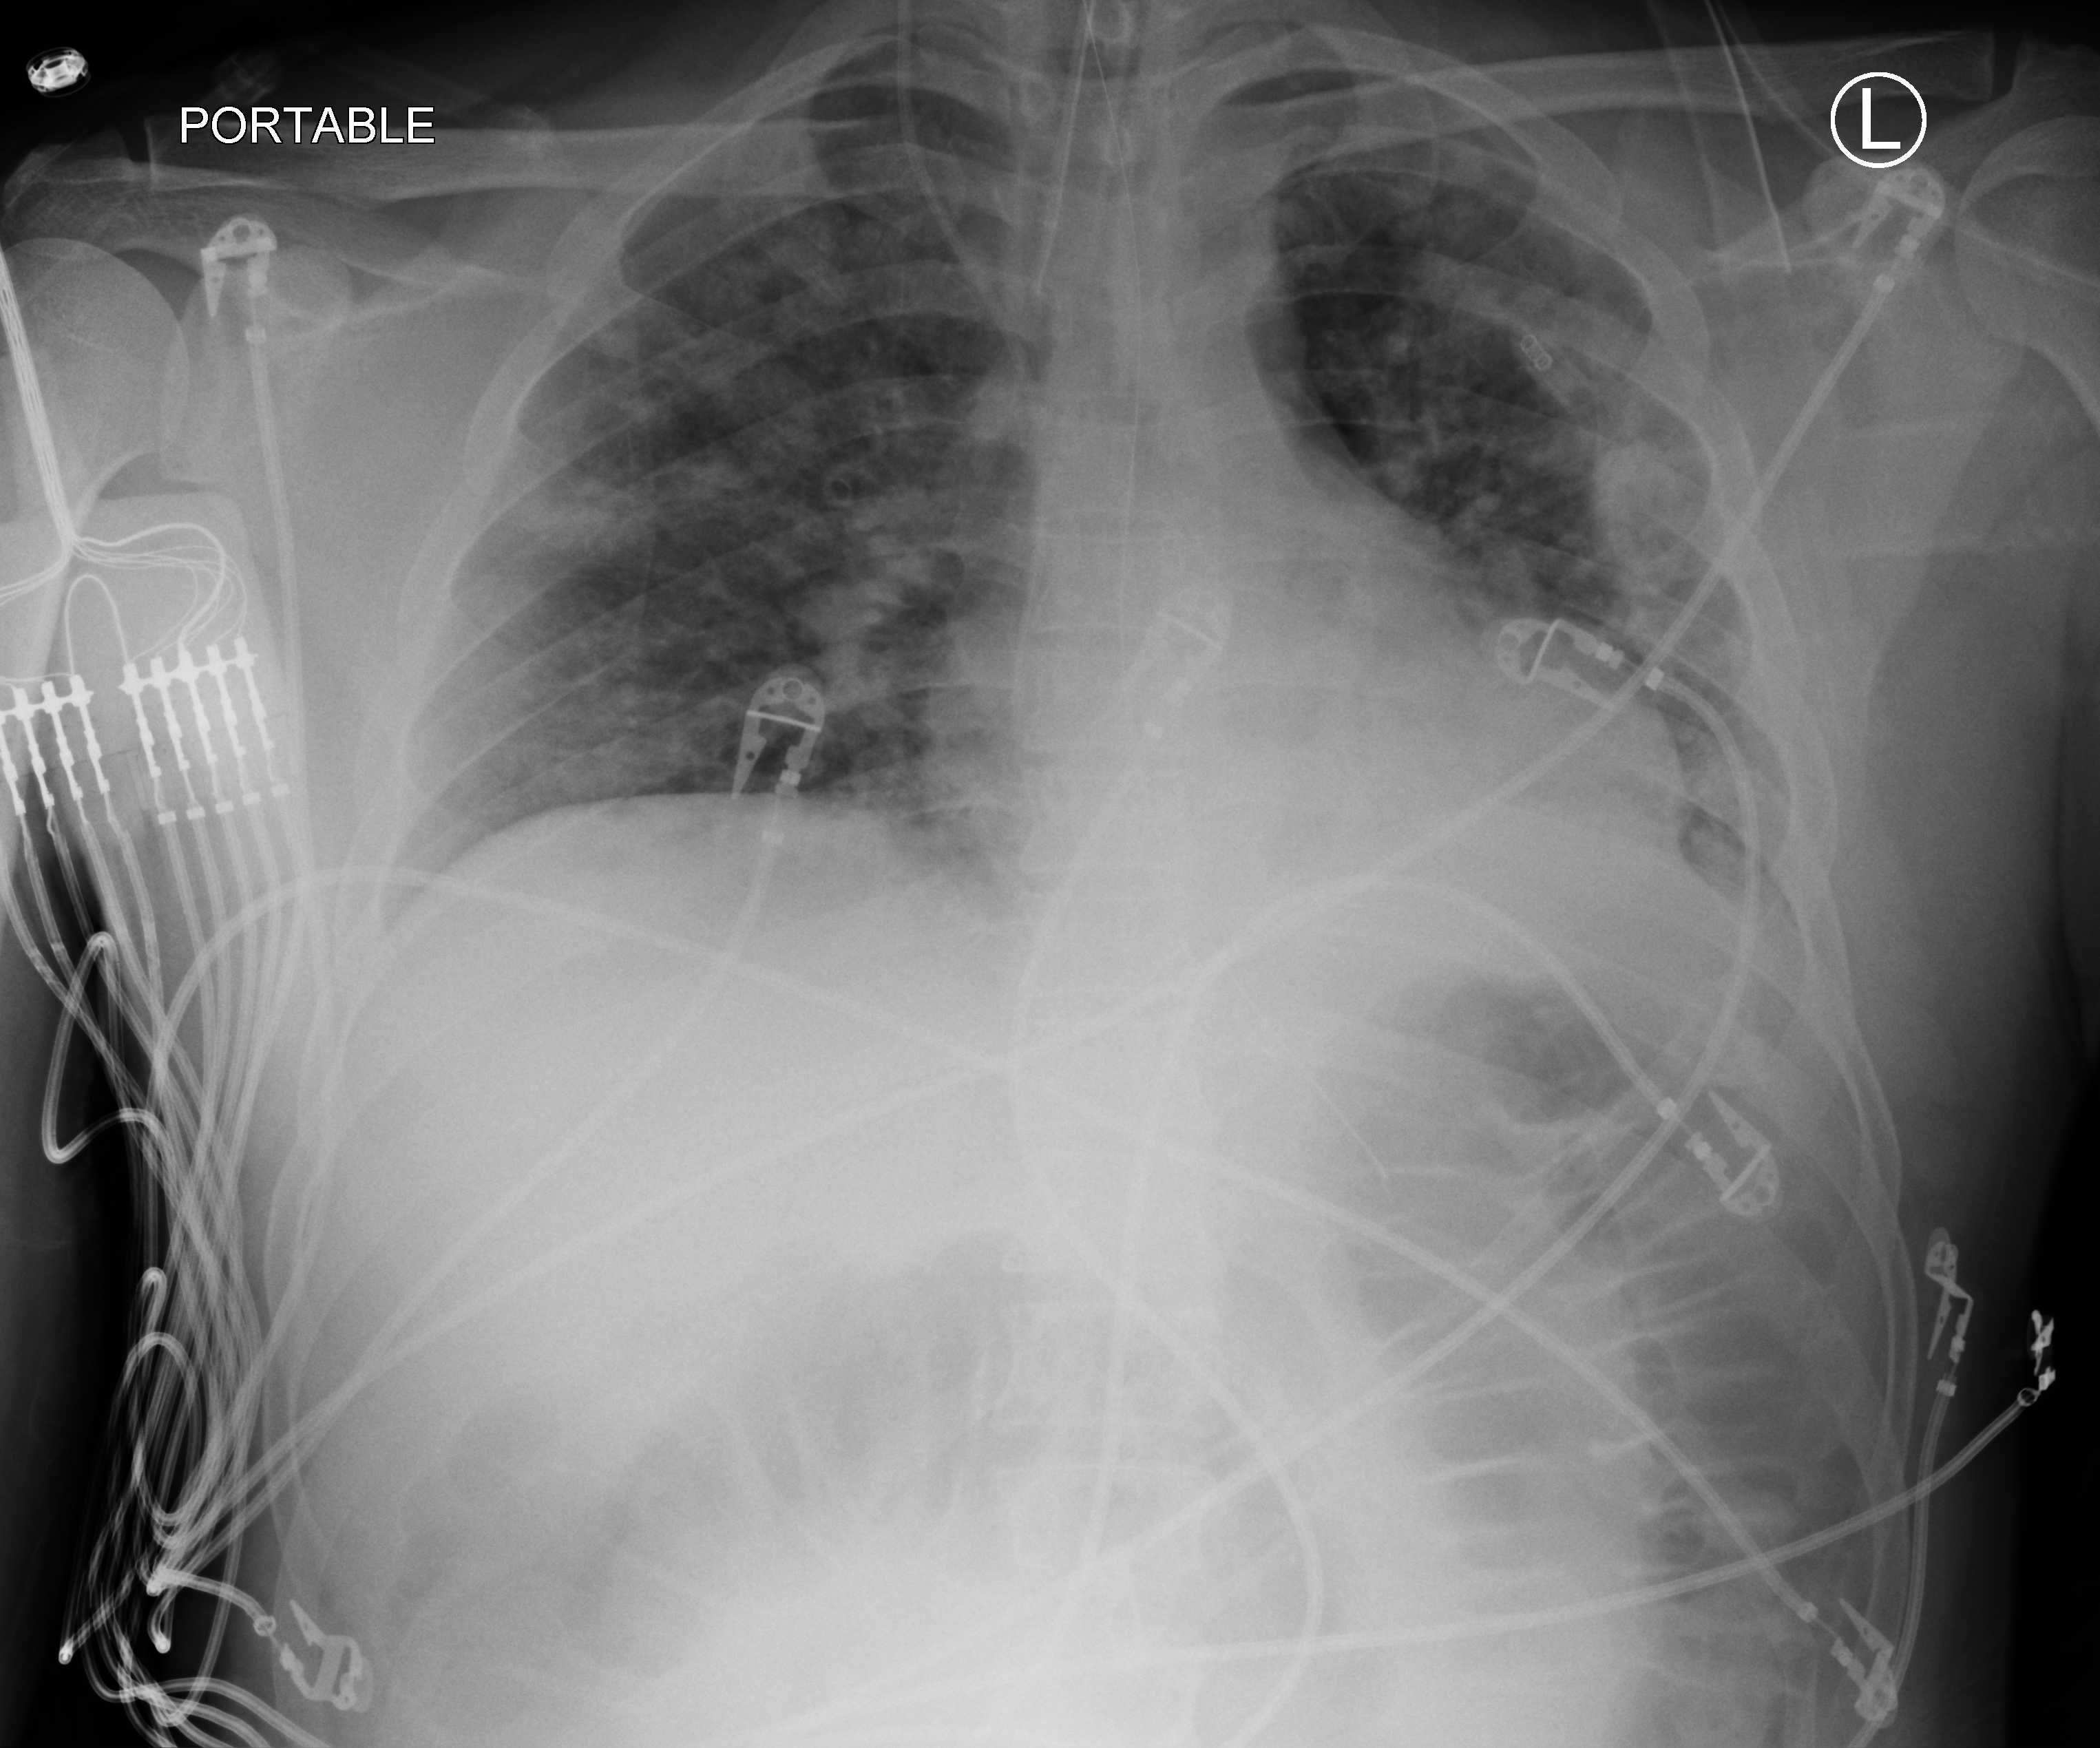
Frontal chest film.
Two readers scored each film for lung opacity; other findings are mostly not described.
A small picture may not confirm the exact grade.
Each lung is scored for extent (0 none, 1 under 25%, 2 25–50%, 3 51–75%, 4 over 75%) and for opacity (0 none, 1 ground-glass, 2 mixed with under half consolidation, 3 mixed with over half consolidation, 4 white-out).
{"reads": [{"right_extent": 3, "right_opacity": 1, "left_extent": 3, "left_opacity": 1}, {"right_extent": 4, "right_opacity": 2, "left_extent": 4, "left_opacity": 2}]}